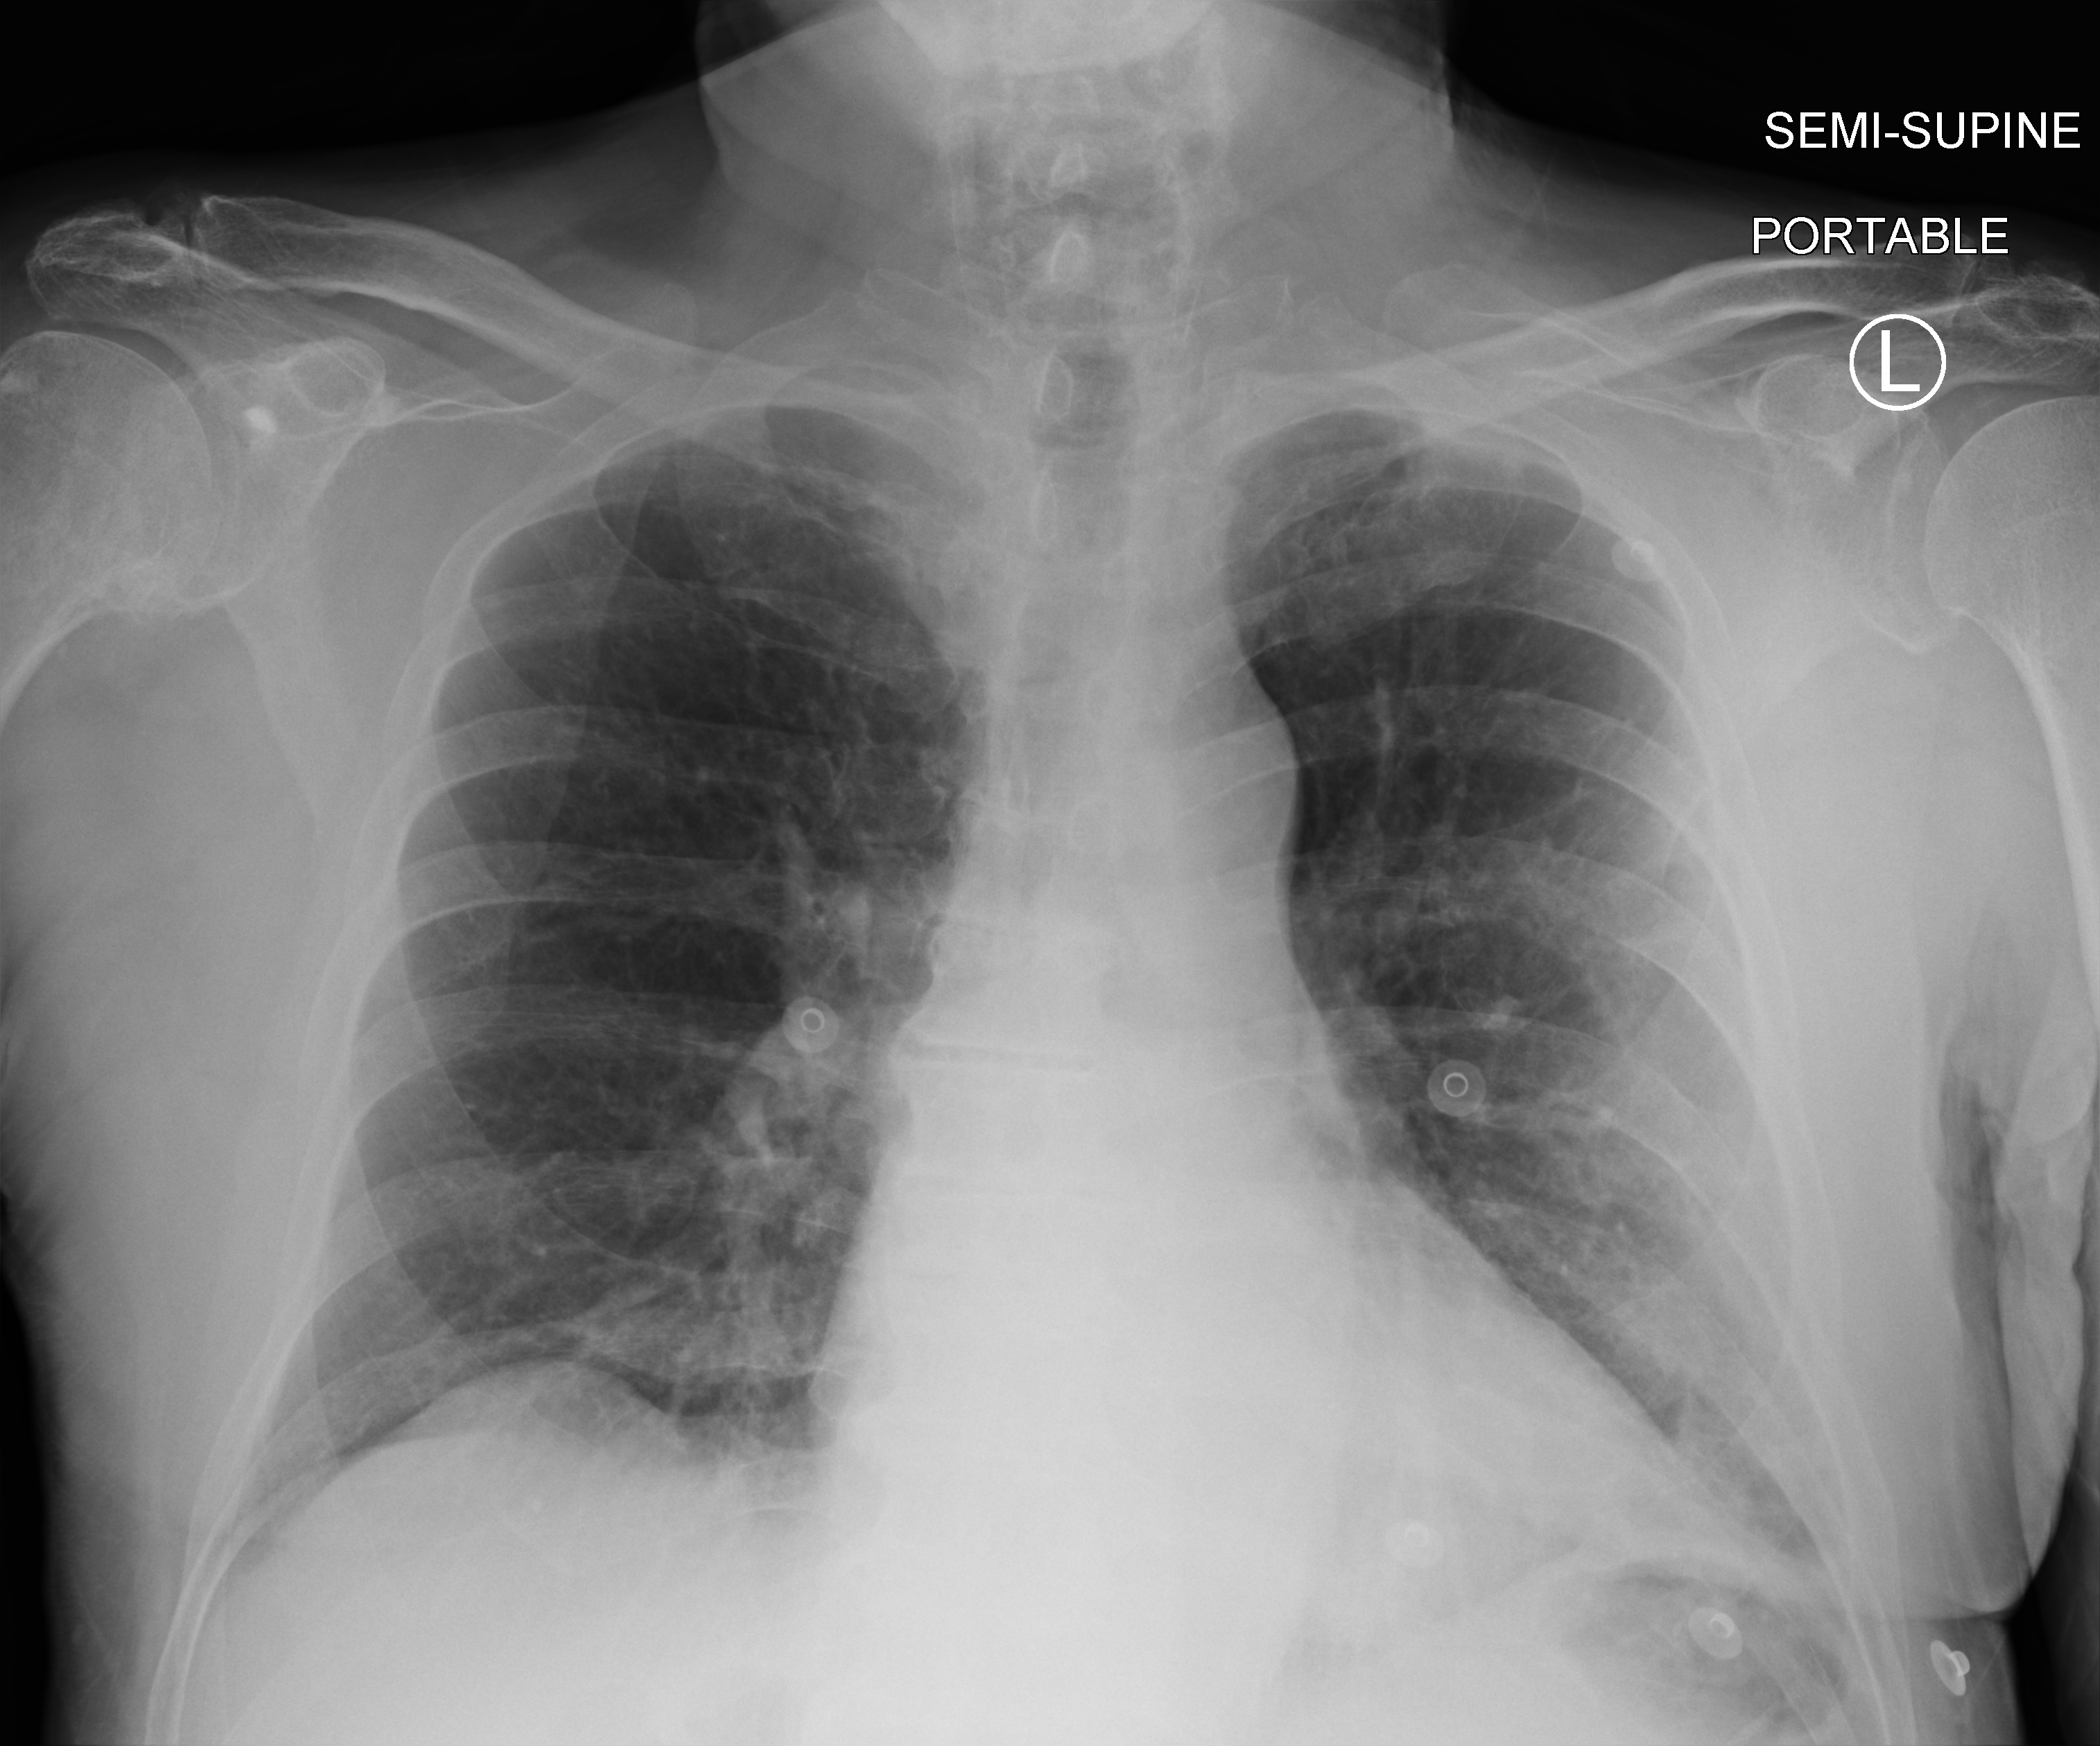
Frontal chest radiograph.
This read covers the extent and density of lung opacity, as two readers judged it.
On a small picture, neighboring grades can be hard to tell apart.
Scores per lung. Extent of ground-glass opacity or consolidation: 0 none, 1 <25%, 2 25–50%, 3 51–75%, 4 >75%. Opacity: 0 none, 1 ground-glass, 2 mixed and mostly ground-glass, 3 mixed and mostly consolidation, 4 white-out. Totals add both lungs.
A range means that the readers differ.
Right lung extent 1, opacity 1; left lung extent 3, opacity 1. Mean totals: extent 4 of 8, opacity 2 of 8.